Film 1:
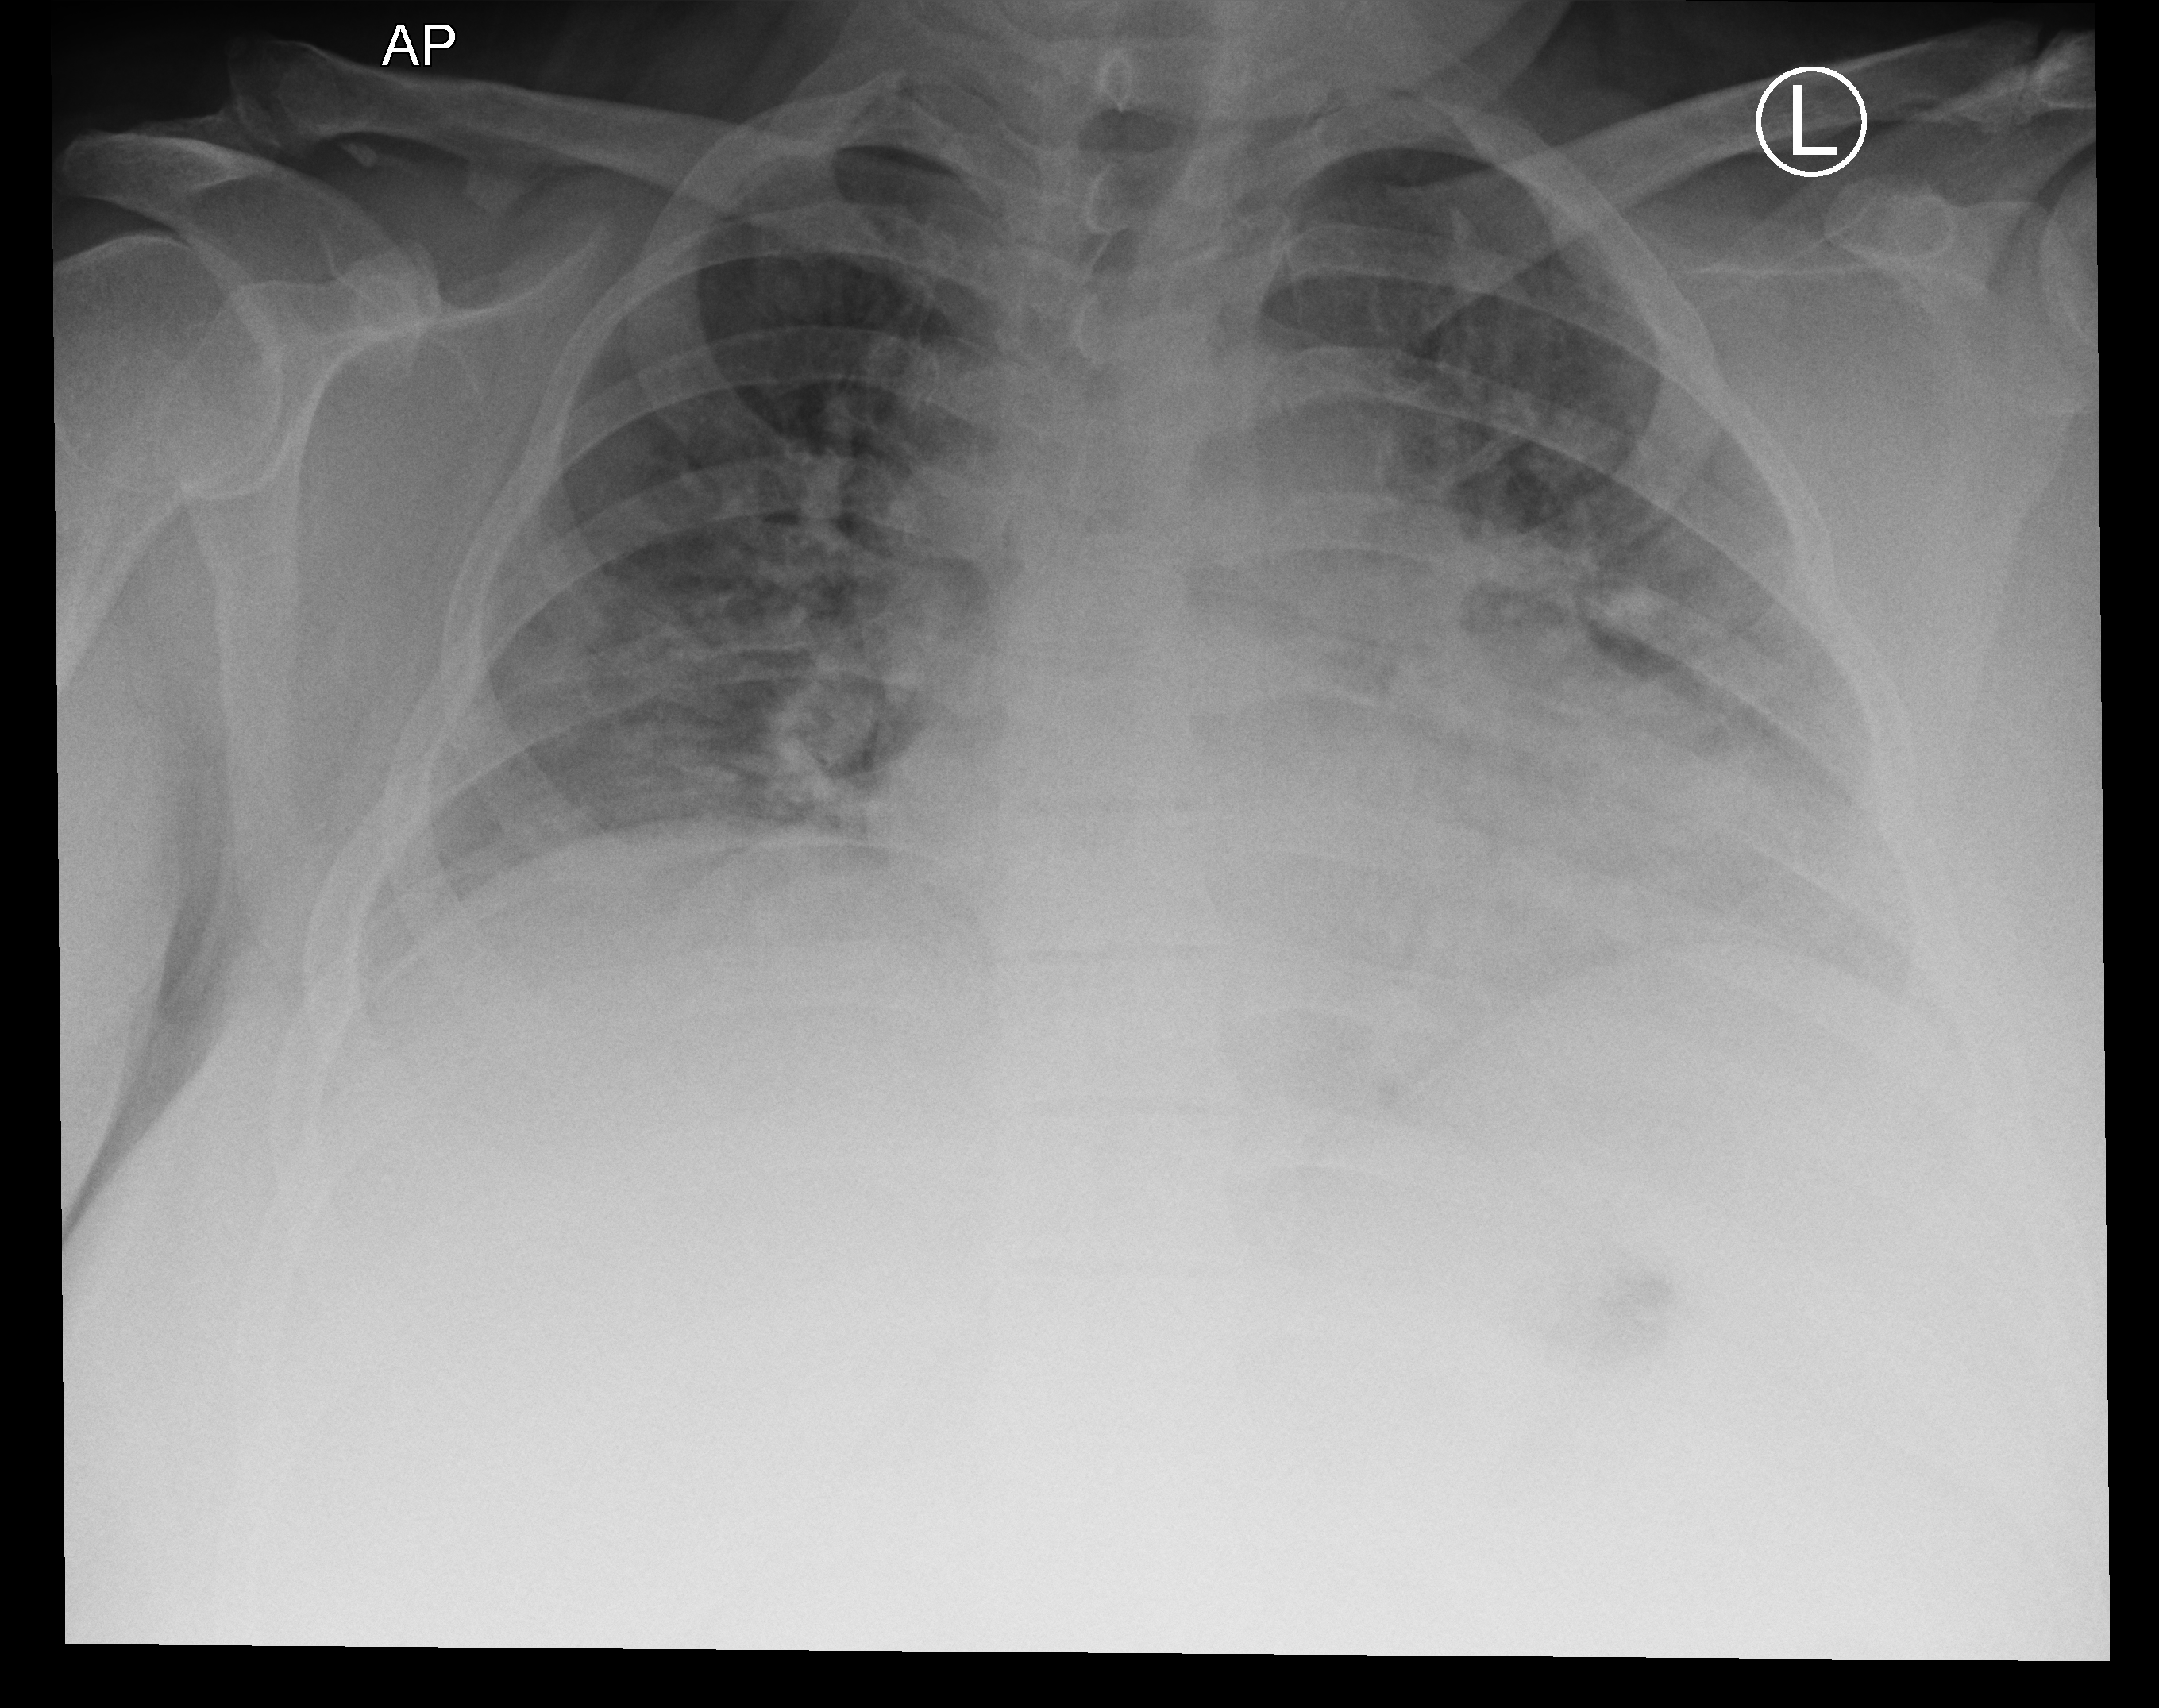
Frontal chest radiograph.
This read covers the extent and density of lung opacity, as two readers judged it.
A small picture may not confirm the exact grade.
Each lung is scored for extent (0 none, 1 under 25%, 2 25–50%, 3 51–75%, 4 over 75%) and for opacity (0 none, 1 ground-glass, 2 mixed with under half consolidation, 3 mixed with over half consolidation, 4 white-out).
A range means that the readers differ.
Right lung extent 3, opacity 2; left lung extent 3–4, opacity 2. Mean totals: extent 6.5 of 8, opacity 4 of 8.
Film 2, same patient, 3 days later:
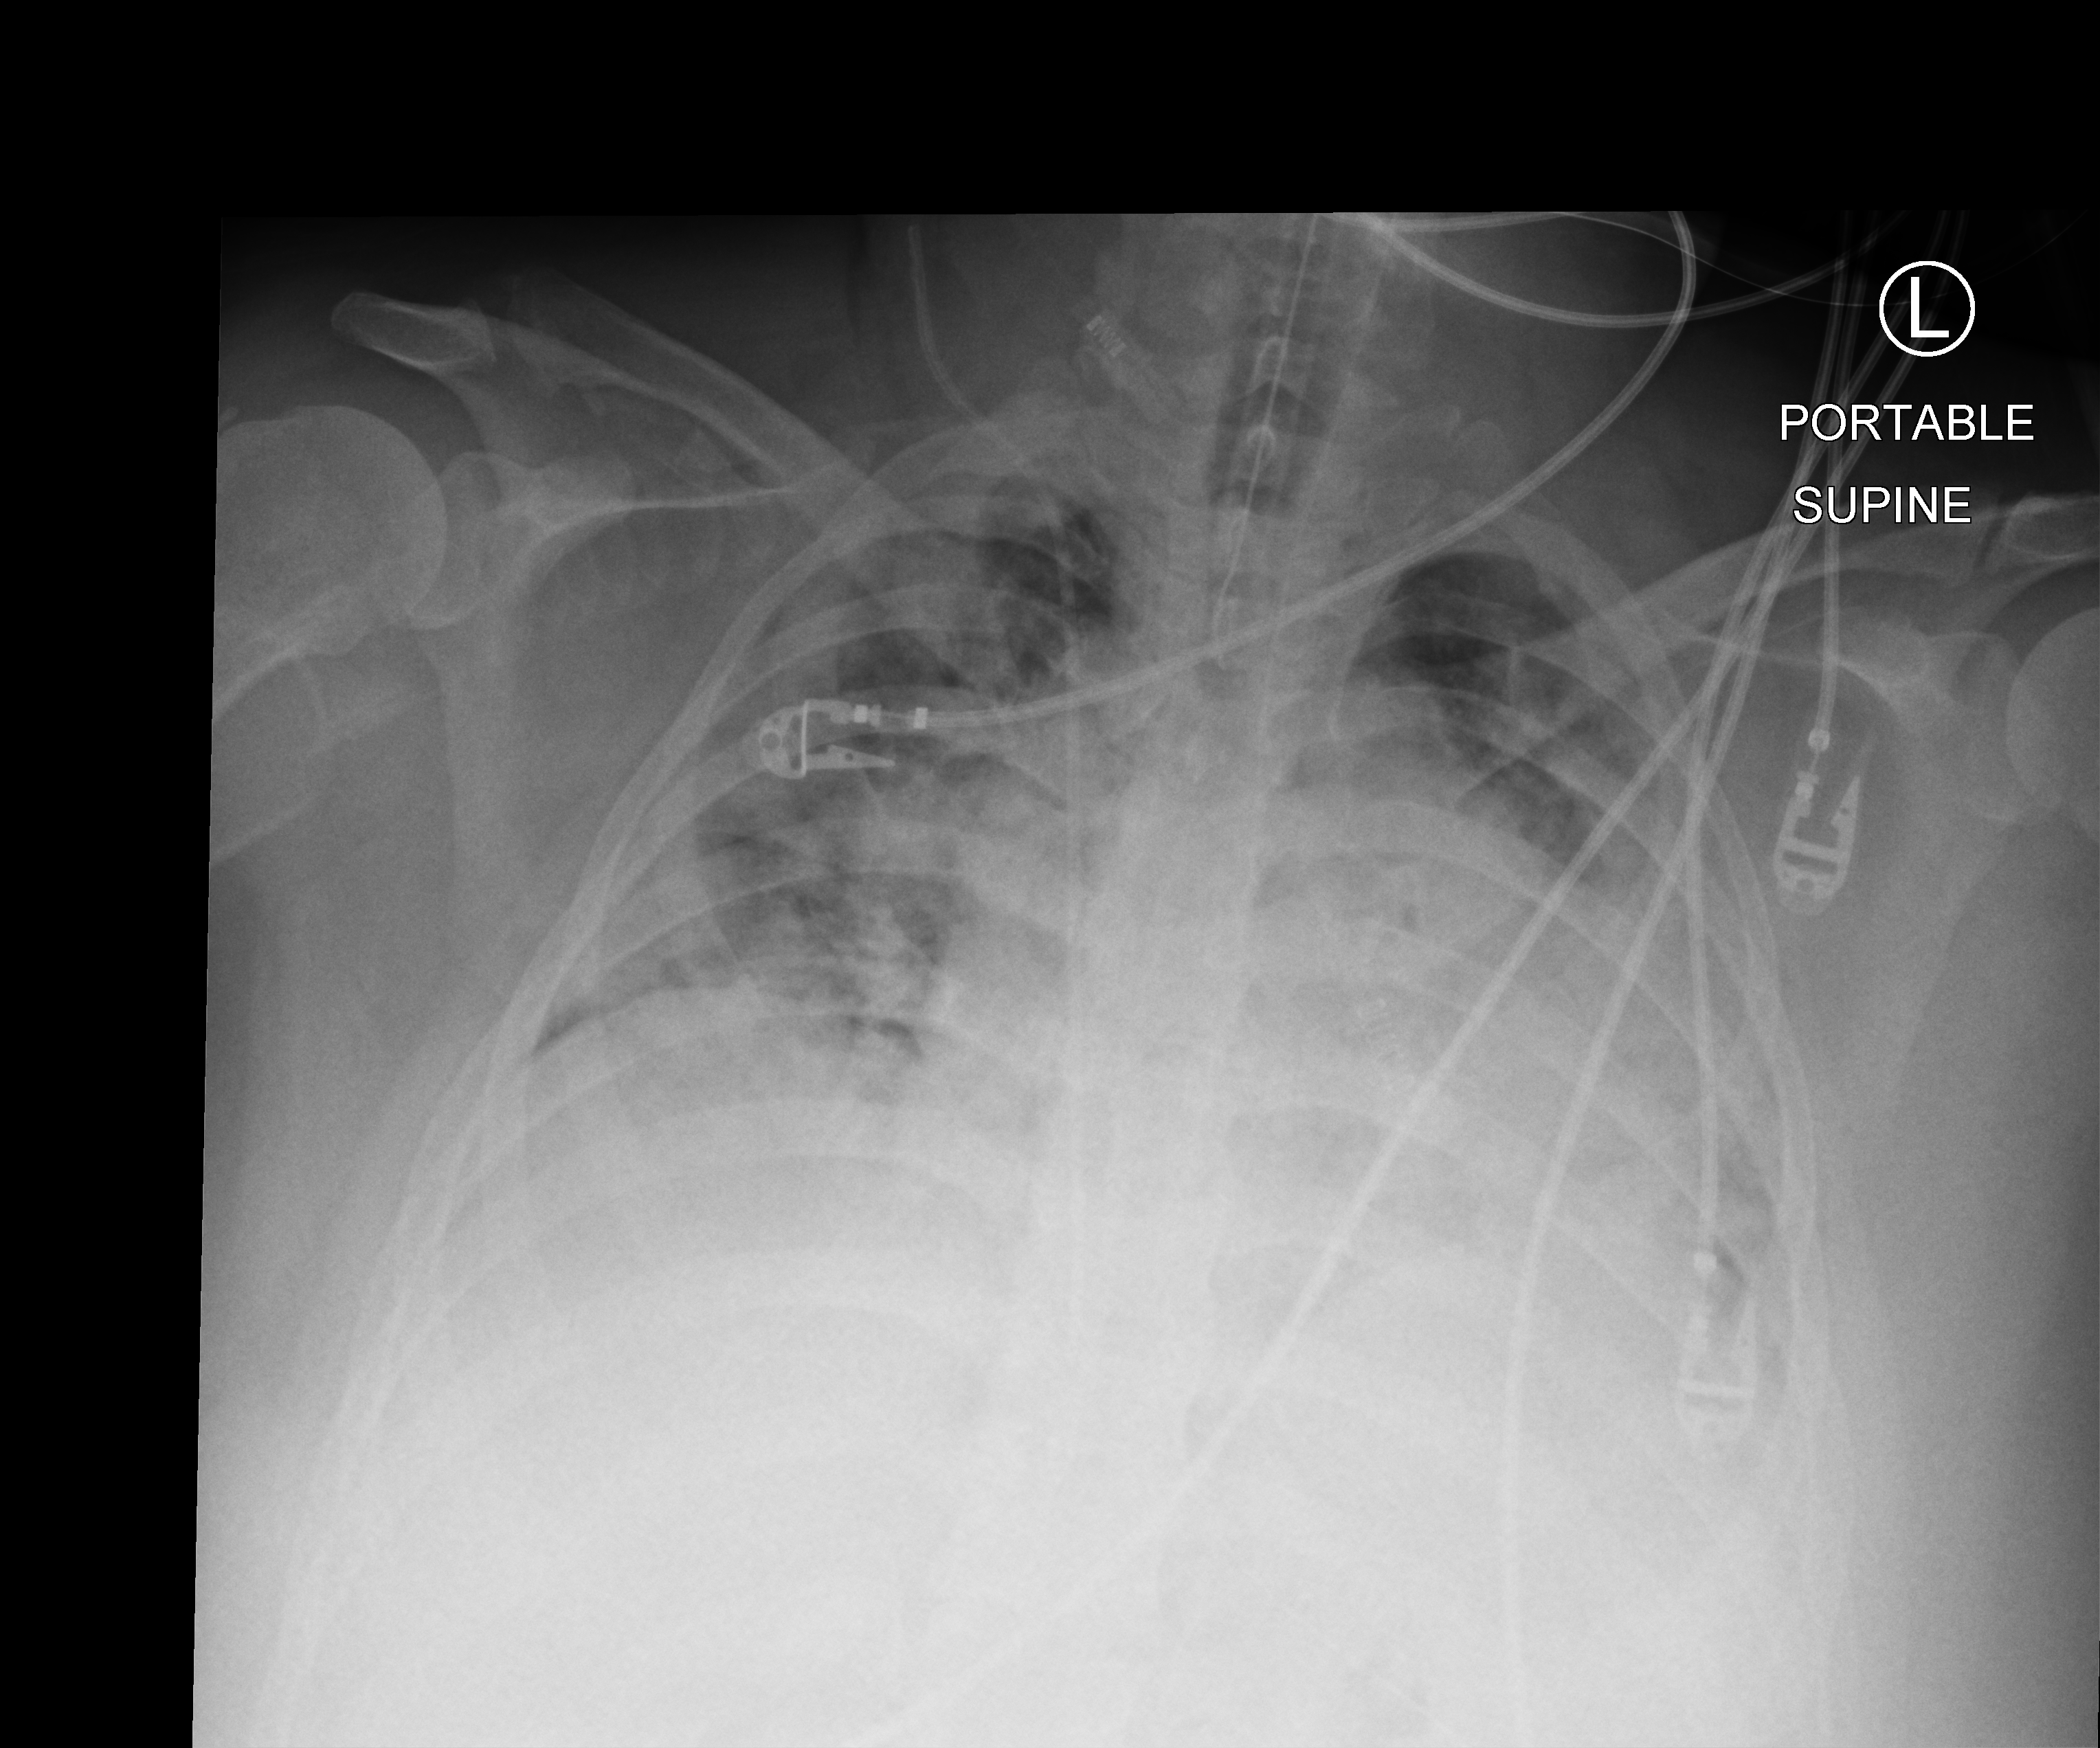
Right lung extent 3–4, opacity 2; left lung extent 4, opacity 3. Mean totals: extent 7.5 of 8, opacity 5 of 8.
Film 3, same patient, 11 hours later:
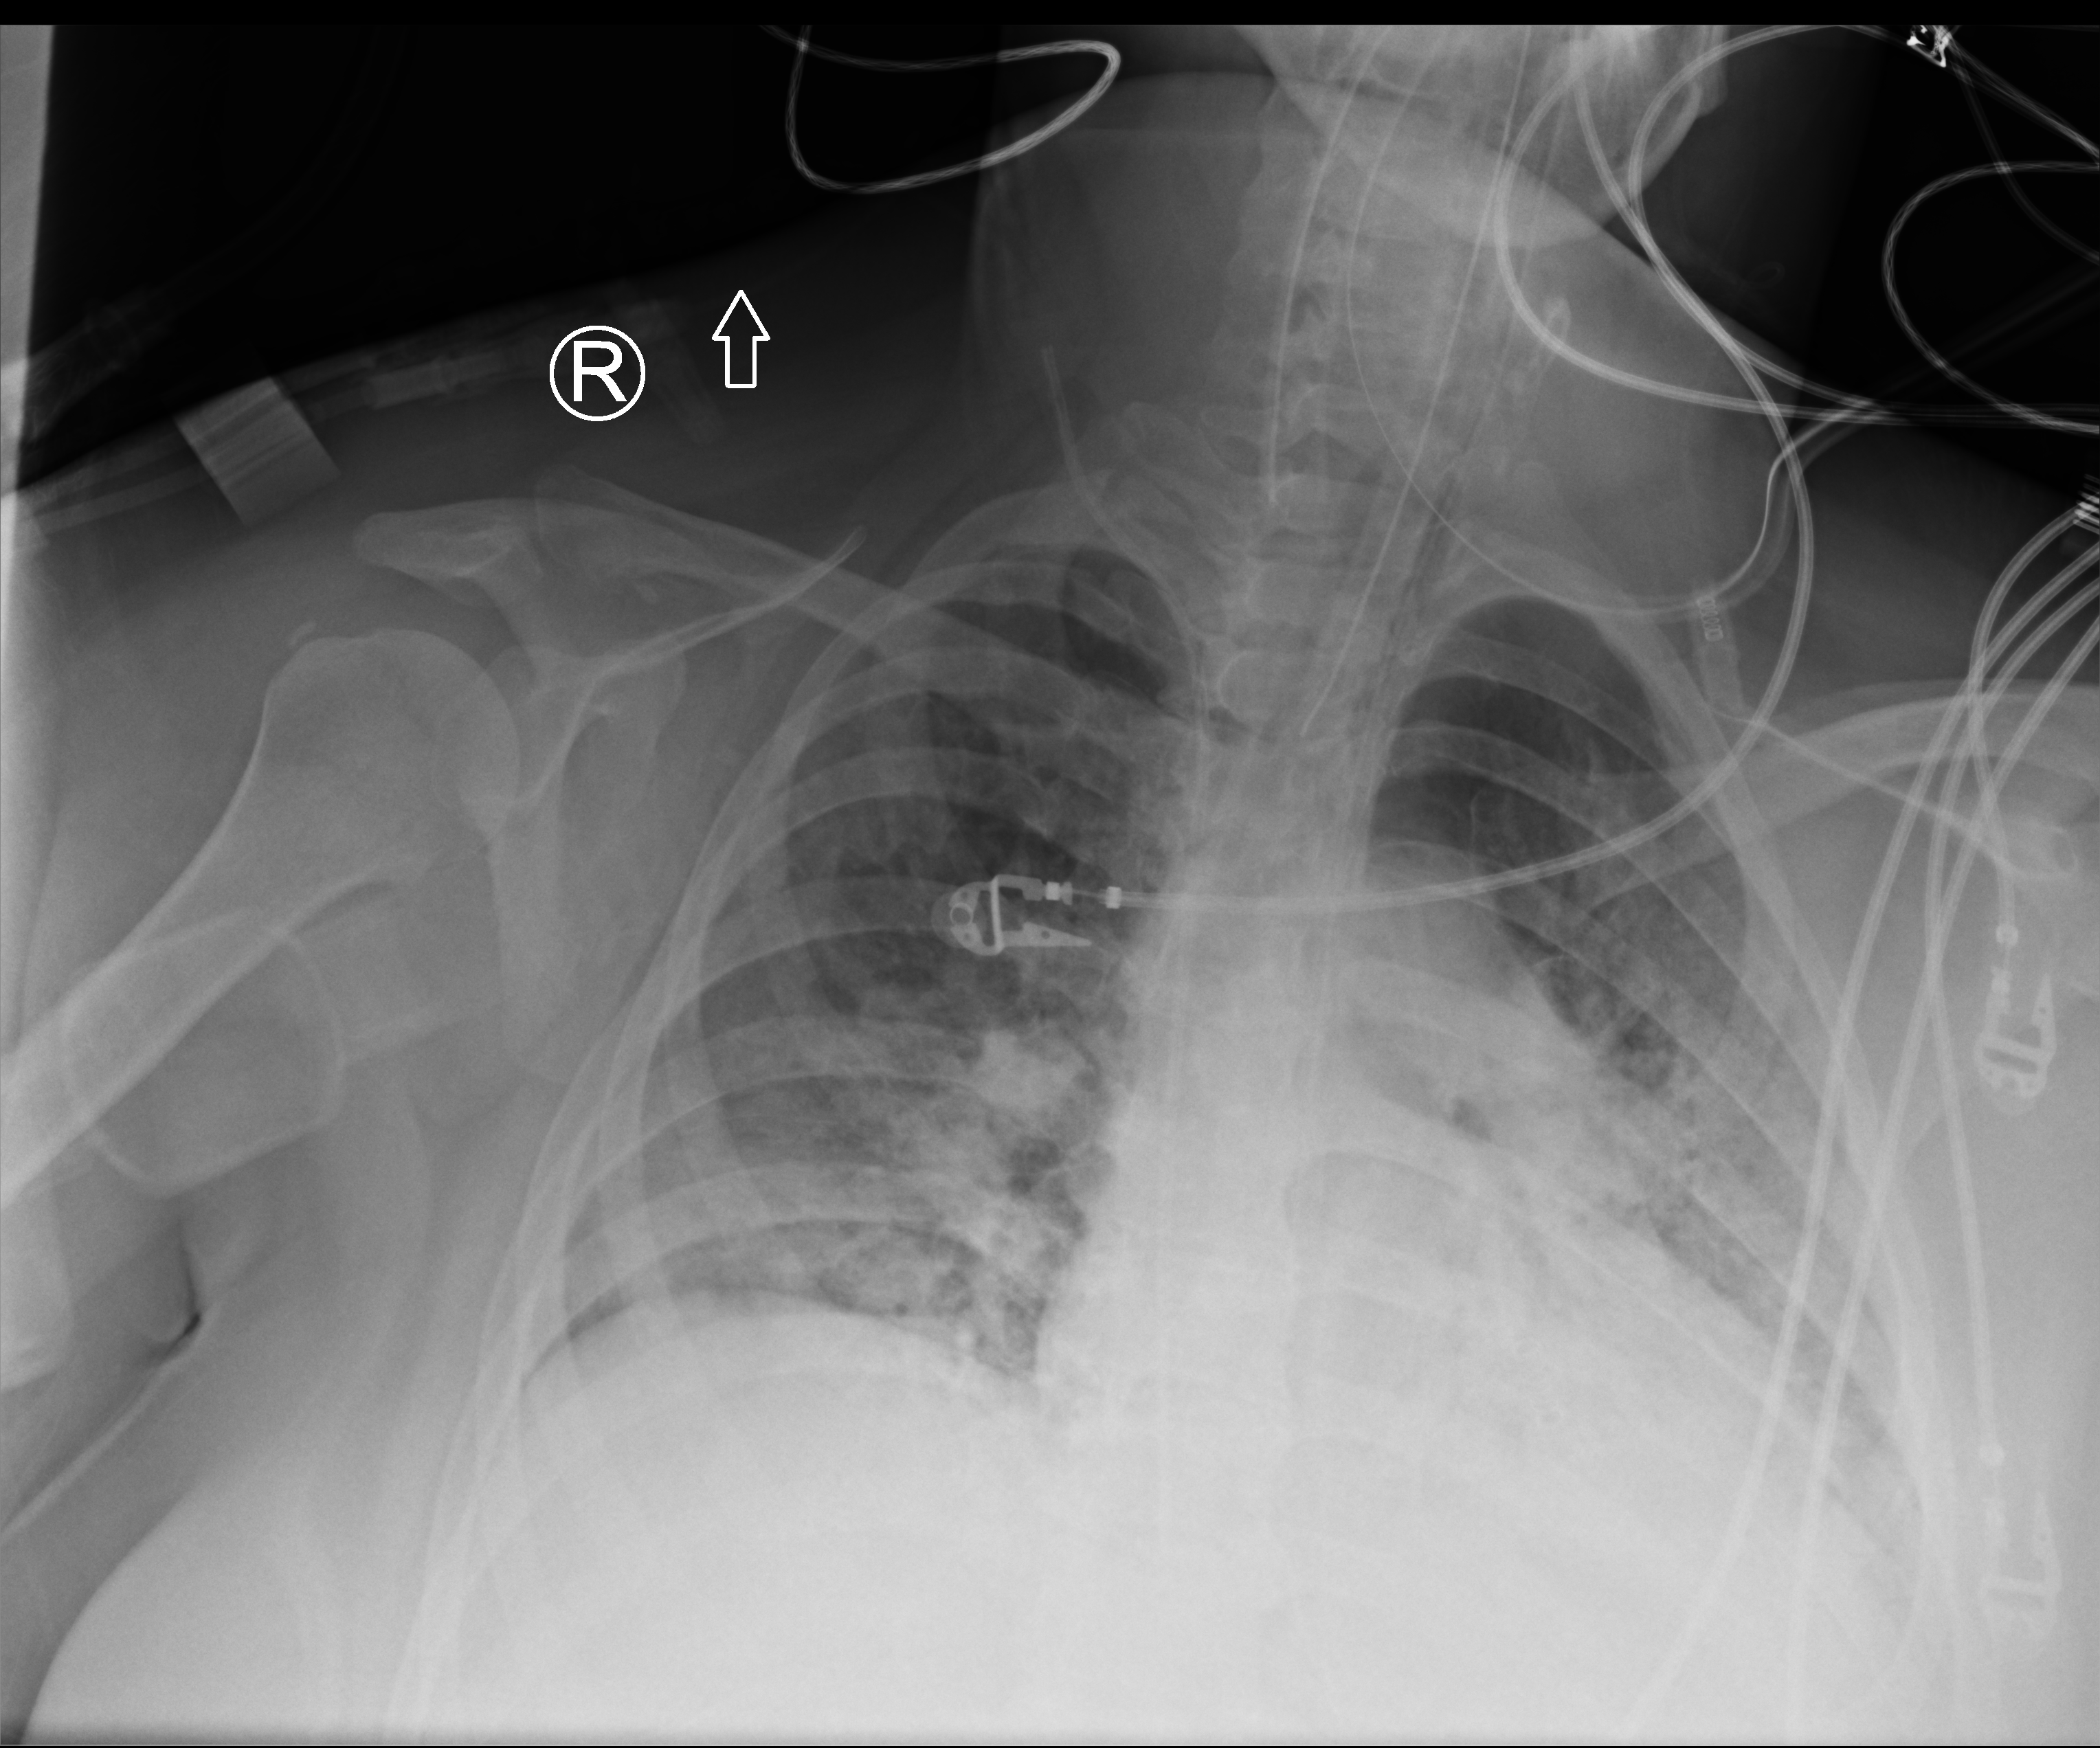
Right lung extent 3–4, opacity 2; left lung extent 3–4, opacity 2. Mean totals: extent 7 of 8, opacity 4 of 8.
Mean total extent rose from 6.5 of 8 on the first film to 7 on the last.